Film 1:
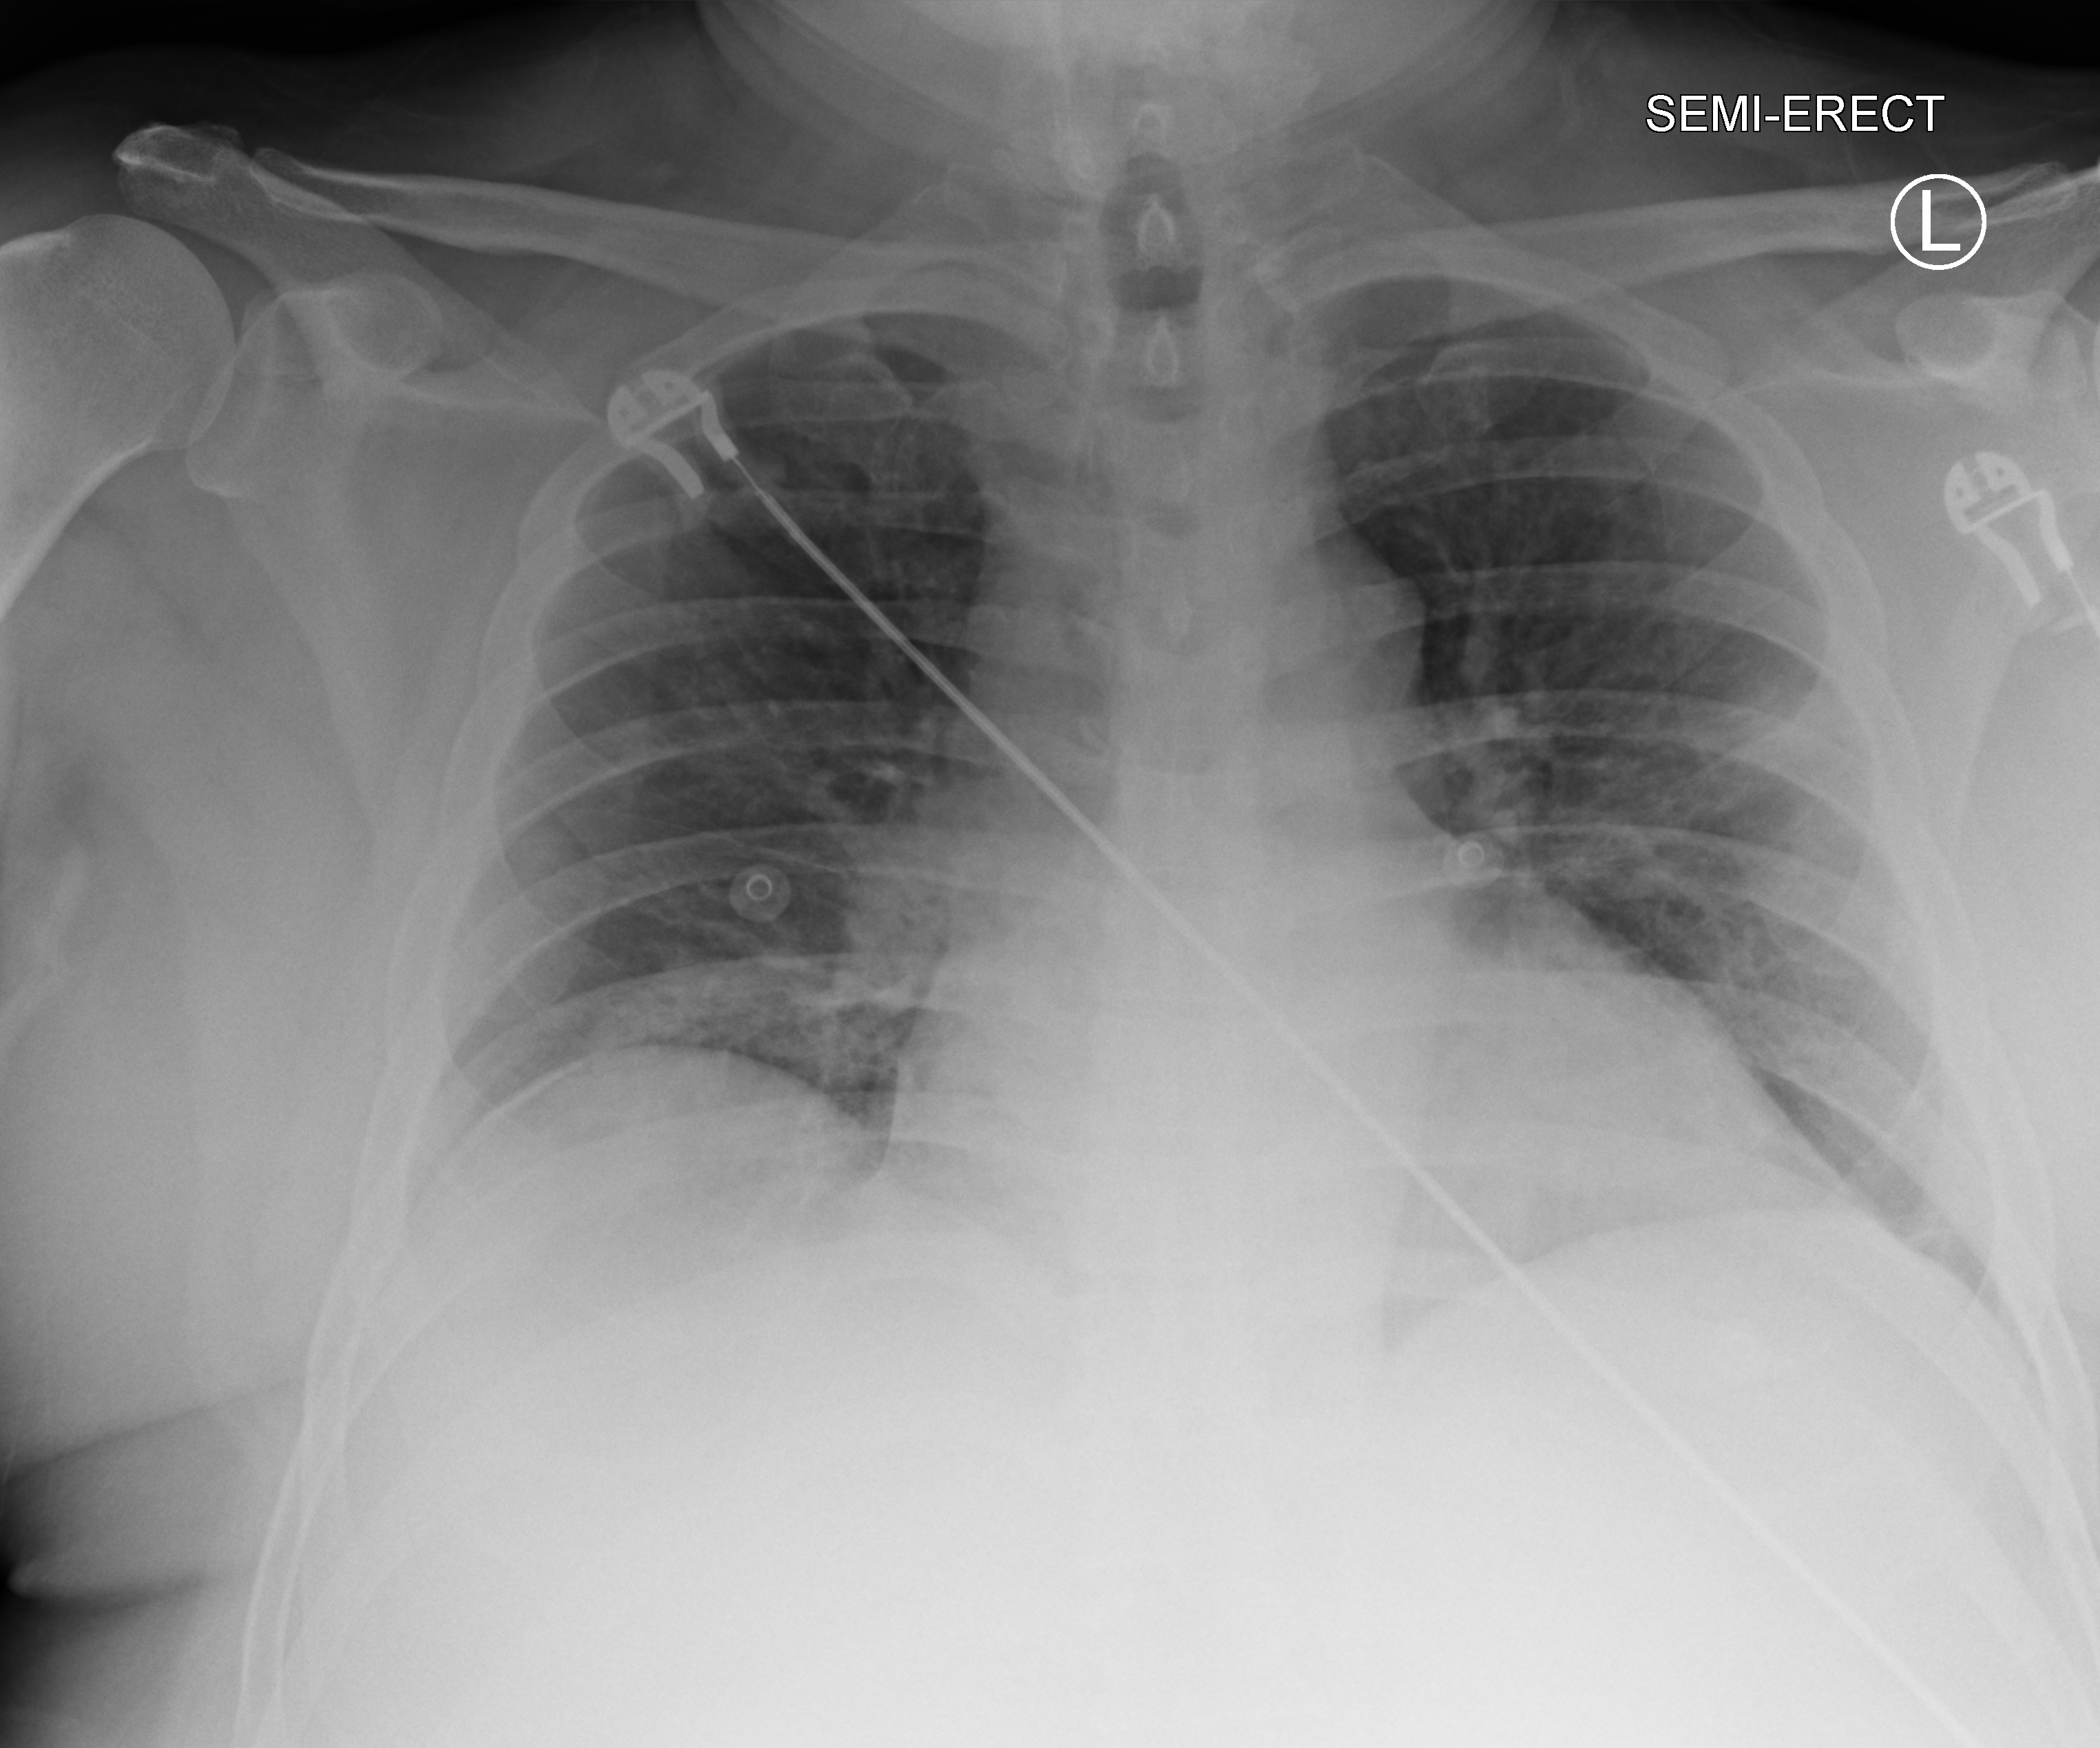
Frontal chest film.
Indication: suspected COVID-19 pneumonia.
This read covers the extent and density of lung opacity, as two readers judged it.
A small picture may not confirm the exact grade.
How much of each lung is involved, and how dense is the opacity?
Right lung: mixed opacity, mostly ground-glass, involving up to 50% (readers differ). Left lung: mixed opacity, mostly ground-glass, involving 25–50%.
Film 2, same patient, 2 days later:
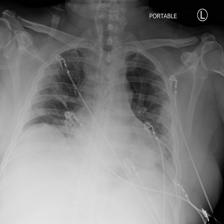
Right lung: mixed opacity, mostly ground-glass, involving up to 50% (readers differ). Left lung: one reader saw mixed opacity, mostly consolidation, involving 51–75%; the other saw mixed opacity, mostly ground-glass, involving 51–75%.
Mean total extent rose from 3.5 of 8 on the first film to 4.5 on the last.